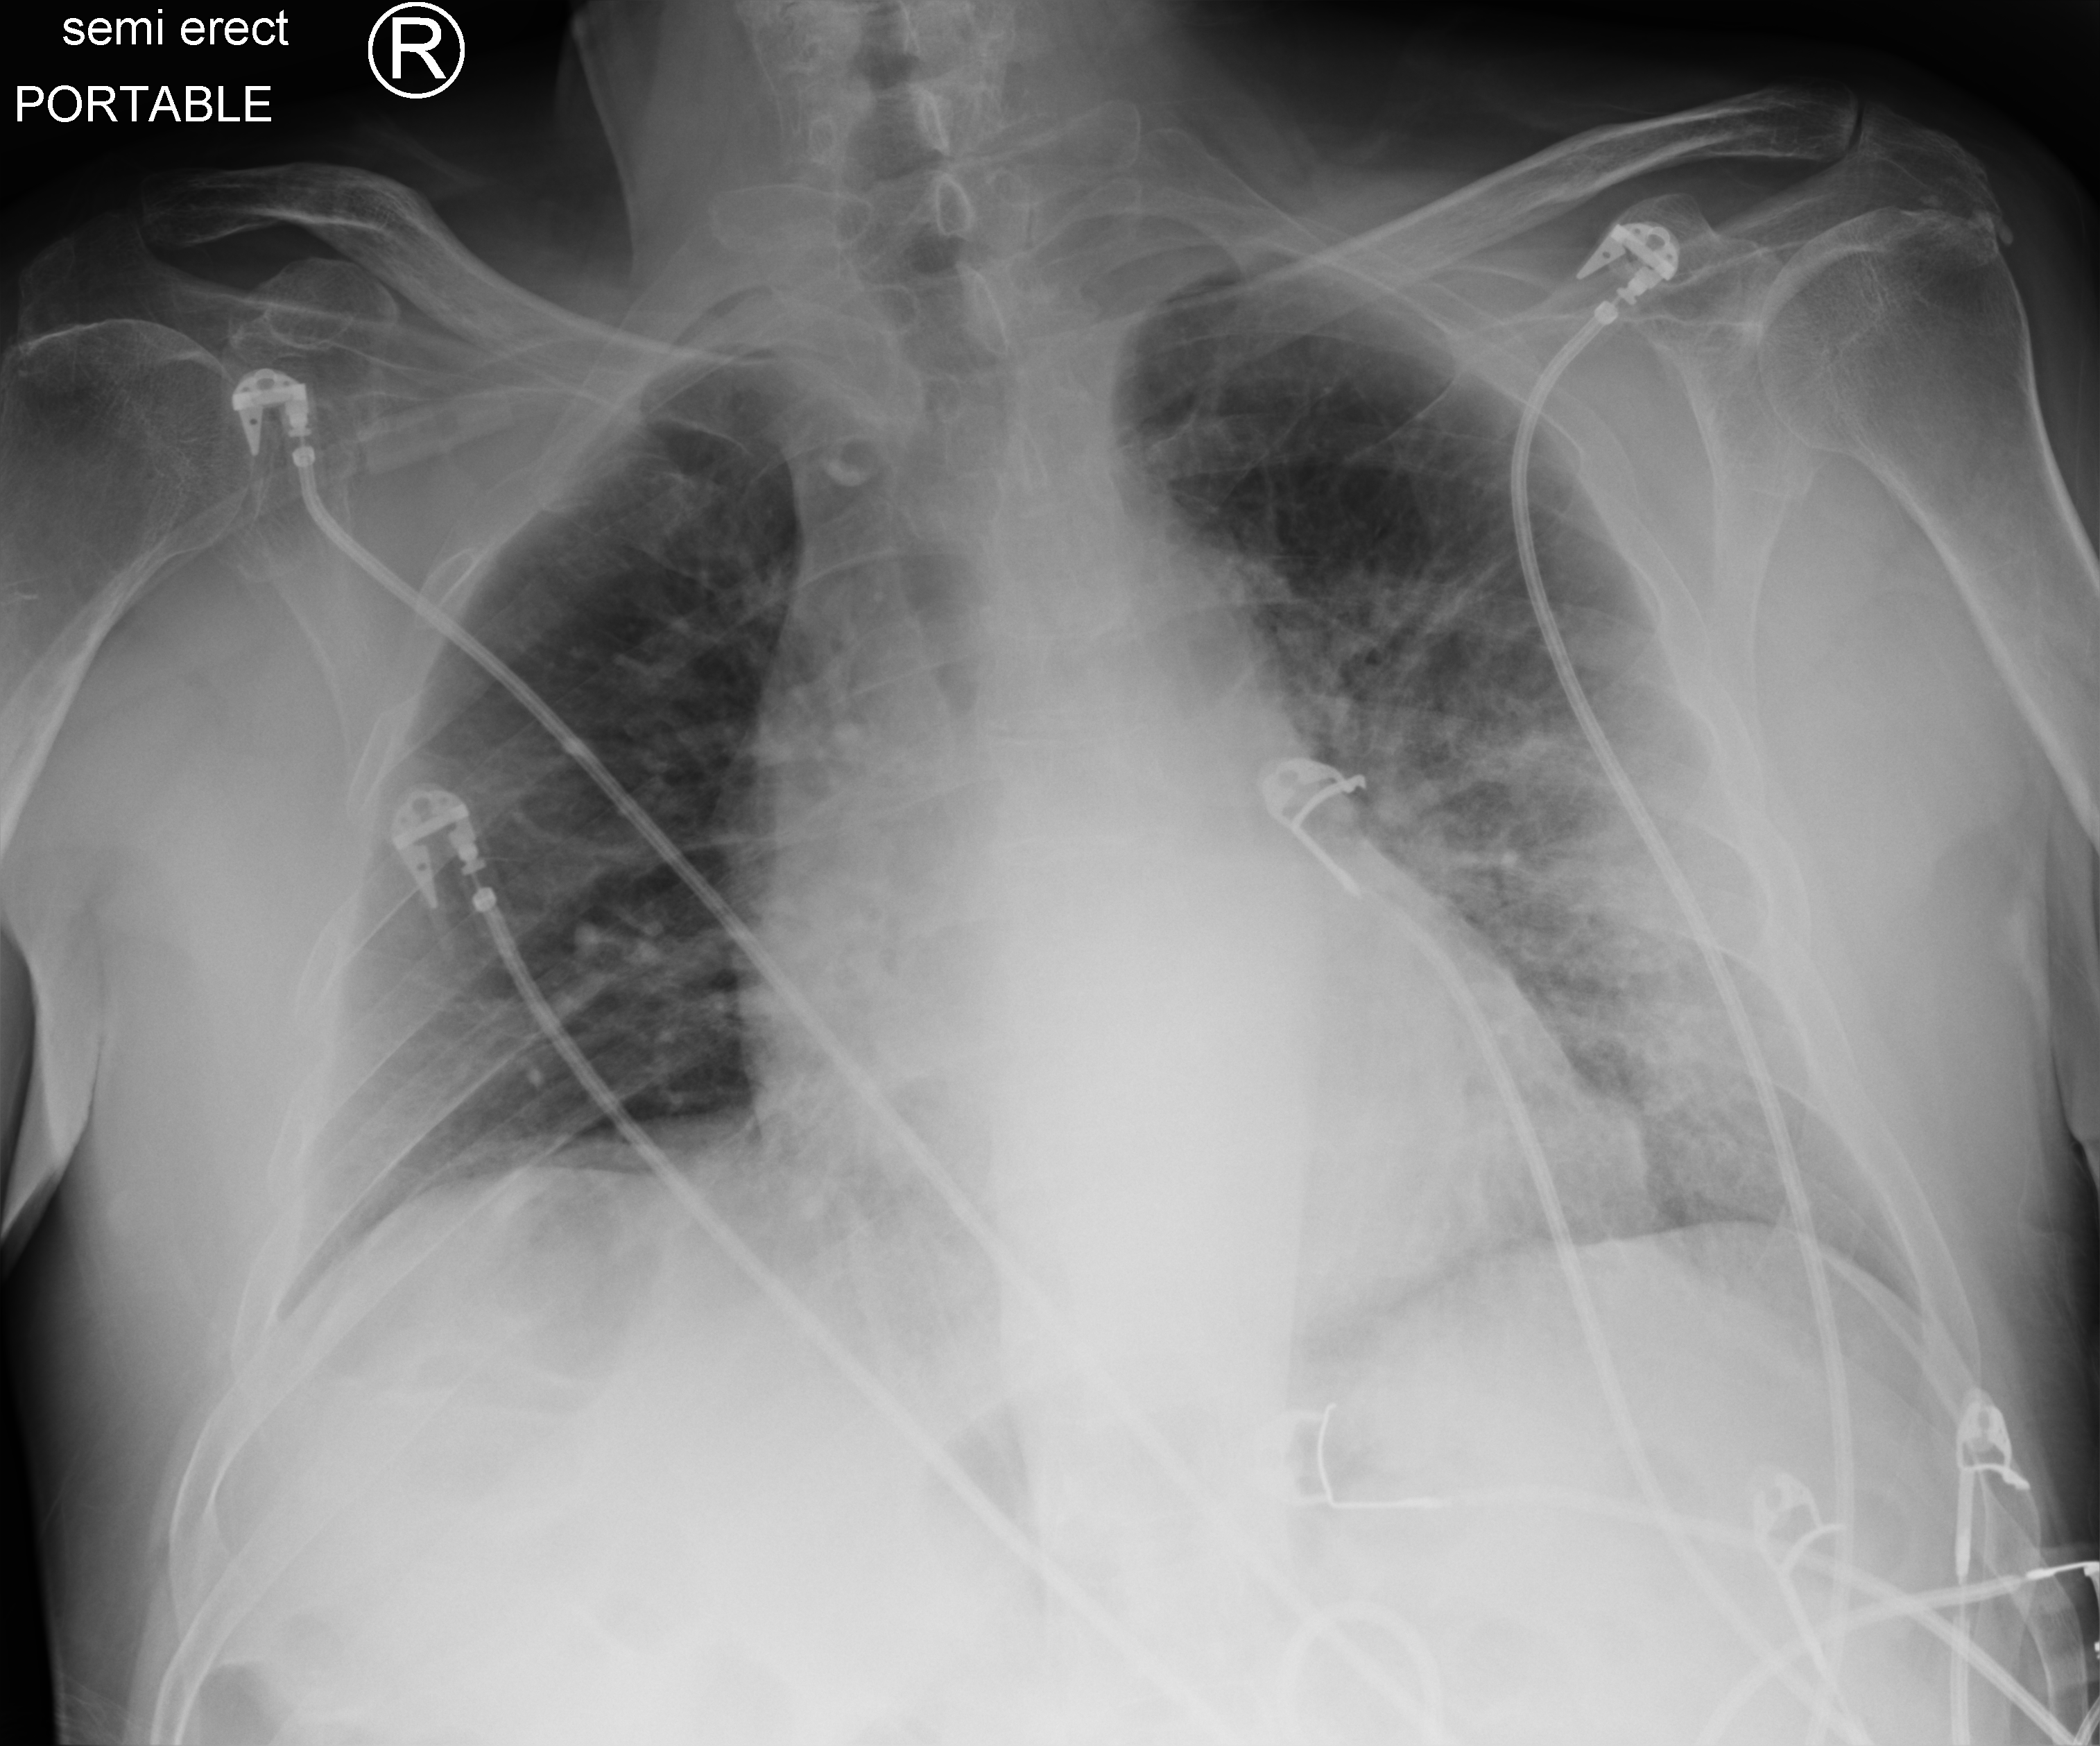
Frontal chest film.
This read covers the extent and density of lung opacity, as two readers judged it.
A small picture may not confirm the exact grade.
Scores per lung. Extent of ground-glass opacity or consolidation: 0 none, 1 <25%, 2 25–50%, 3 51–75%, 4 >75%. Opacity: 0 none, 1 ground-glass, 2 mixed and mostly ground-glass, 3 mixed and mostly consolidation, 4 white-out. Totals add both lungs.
{"reads": [{"right_extent": 0, "right_opacity": 0, "left_extent": 2, "left_opacity": 2}, {"right_extent": 1, "right_opacity": 1, "left_extent": 3, "left_opacity": 2}]}